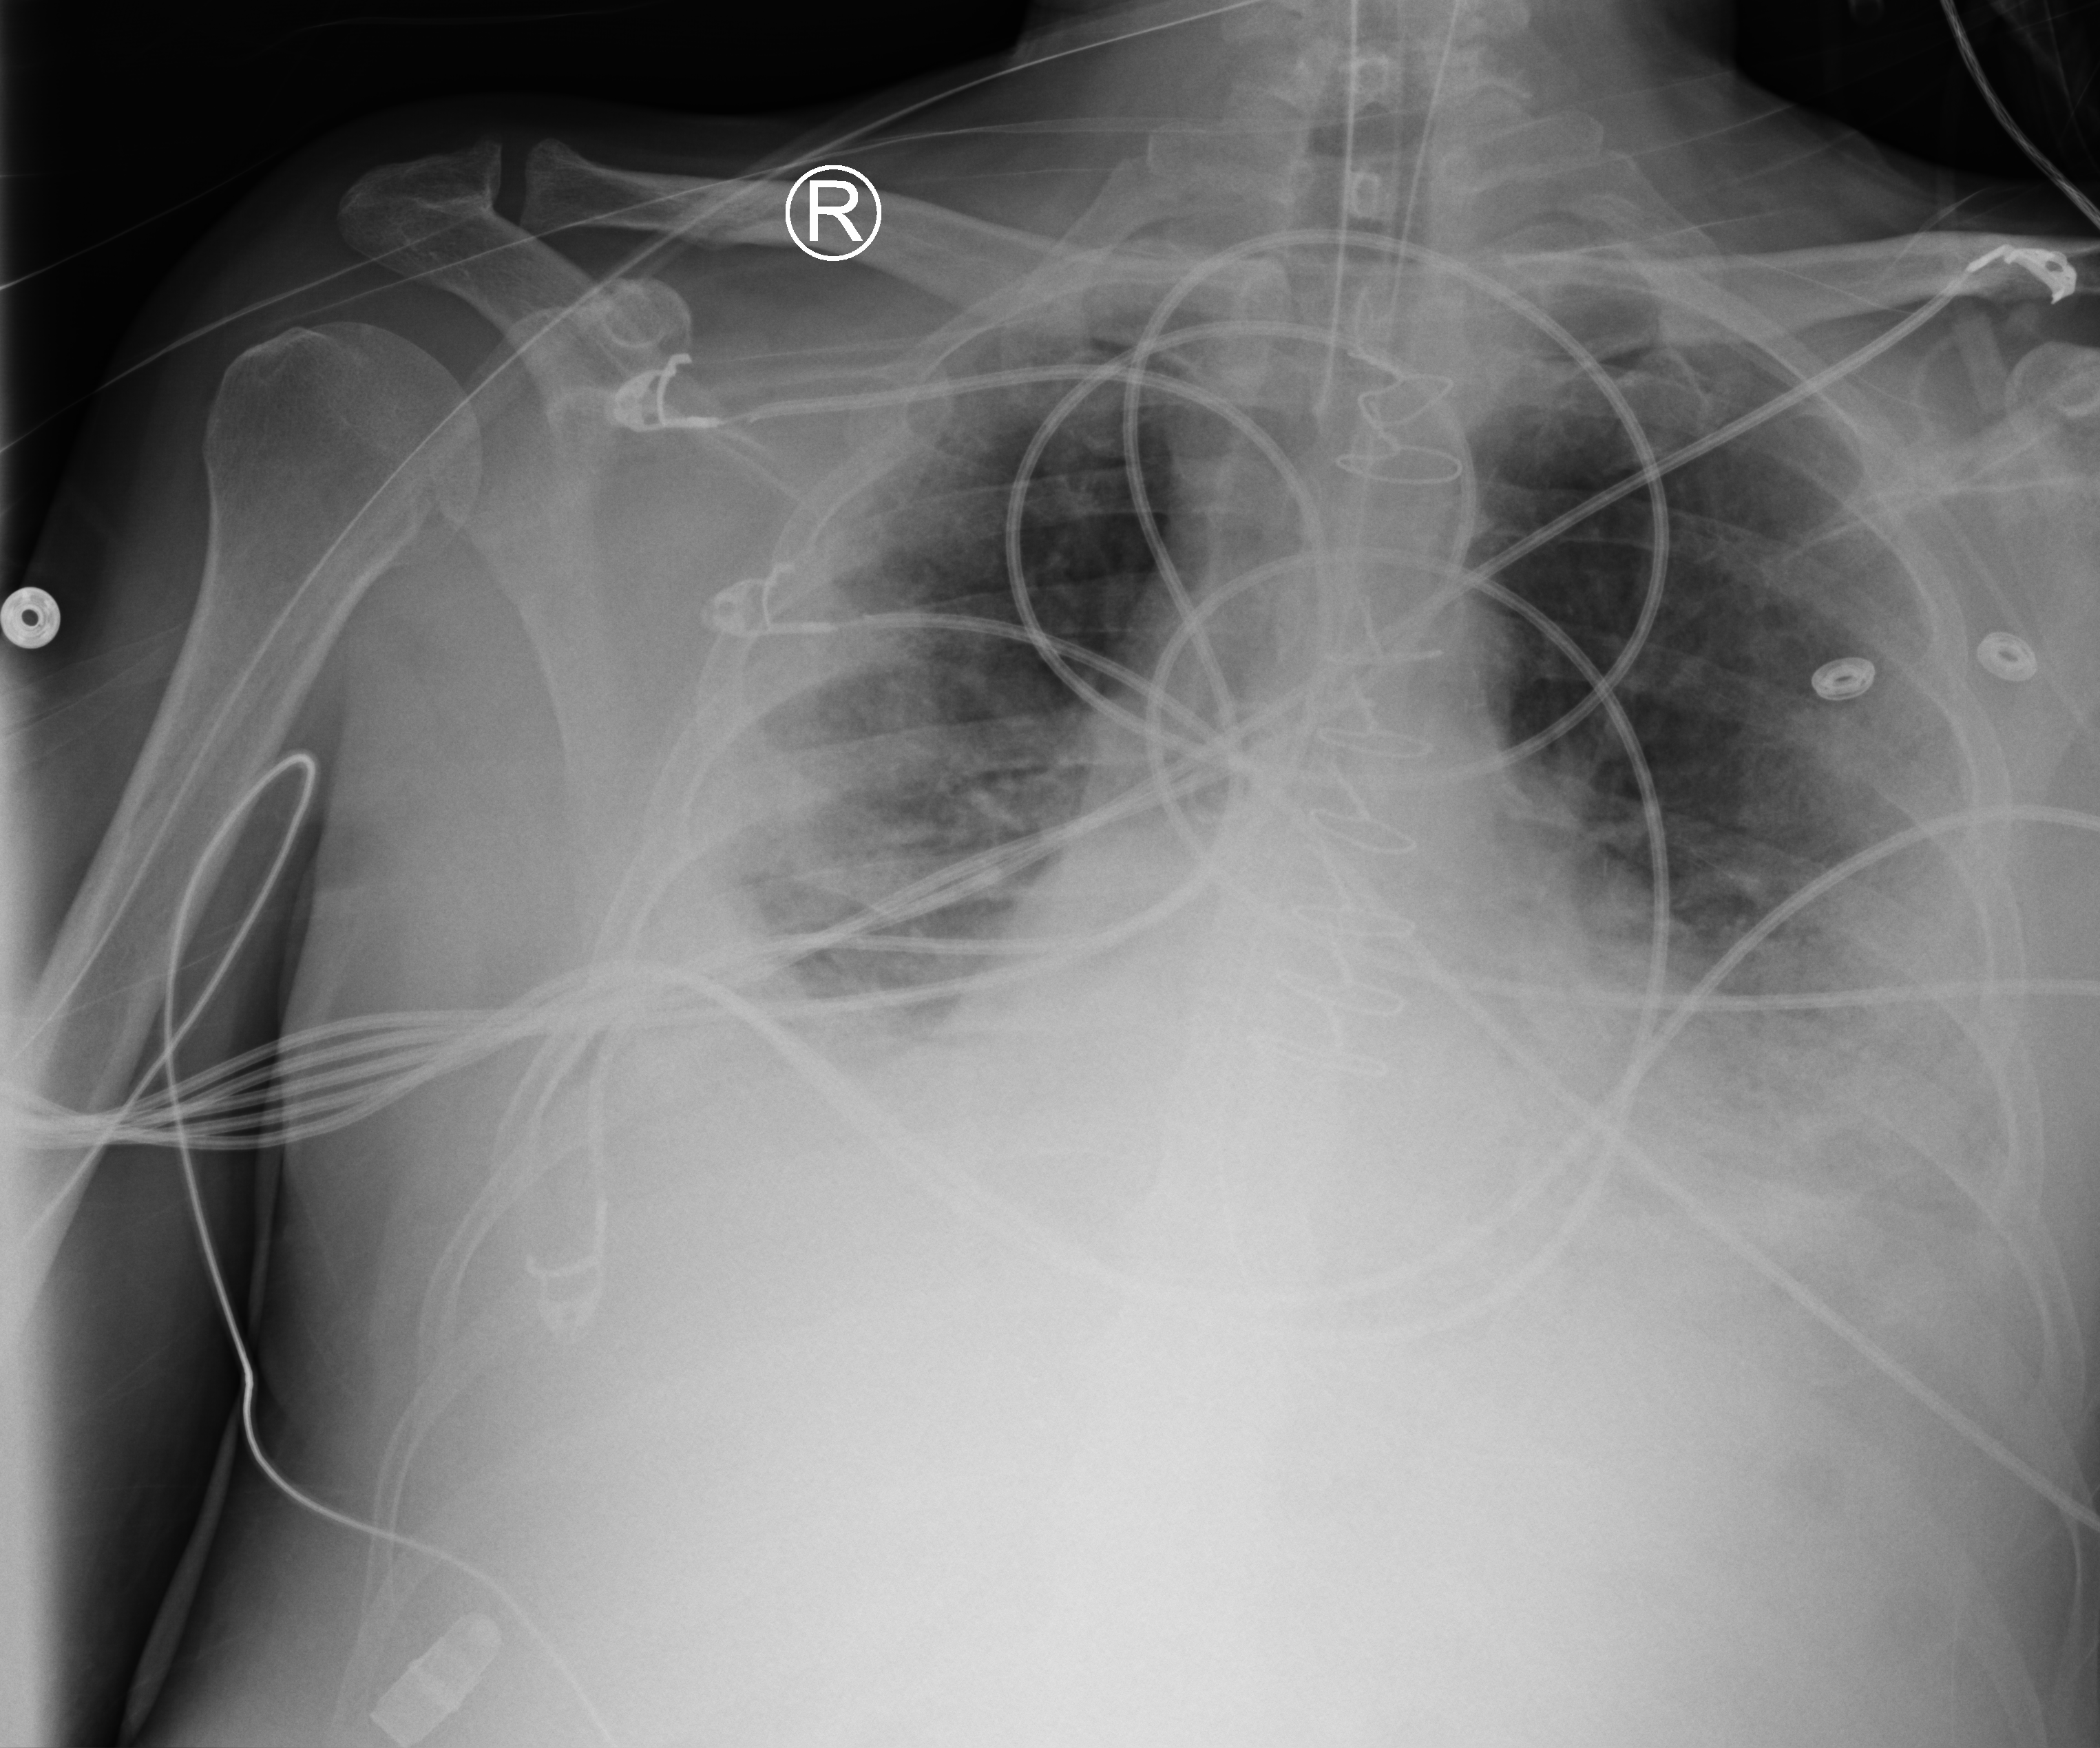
Frontal chest radiograph.
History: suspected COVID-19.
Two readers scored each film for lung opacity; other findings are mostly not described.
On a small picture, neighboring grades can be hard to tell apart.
Right lung: one reader saw ground-glass opacity, involving 51–75%; the other saw mixed opacity, mostly ground-glass, involving 51–75%. Left lung: mixed opacity, mostly ground-glass, involving 25–50%.